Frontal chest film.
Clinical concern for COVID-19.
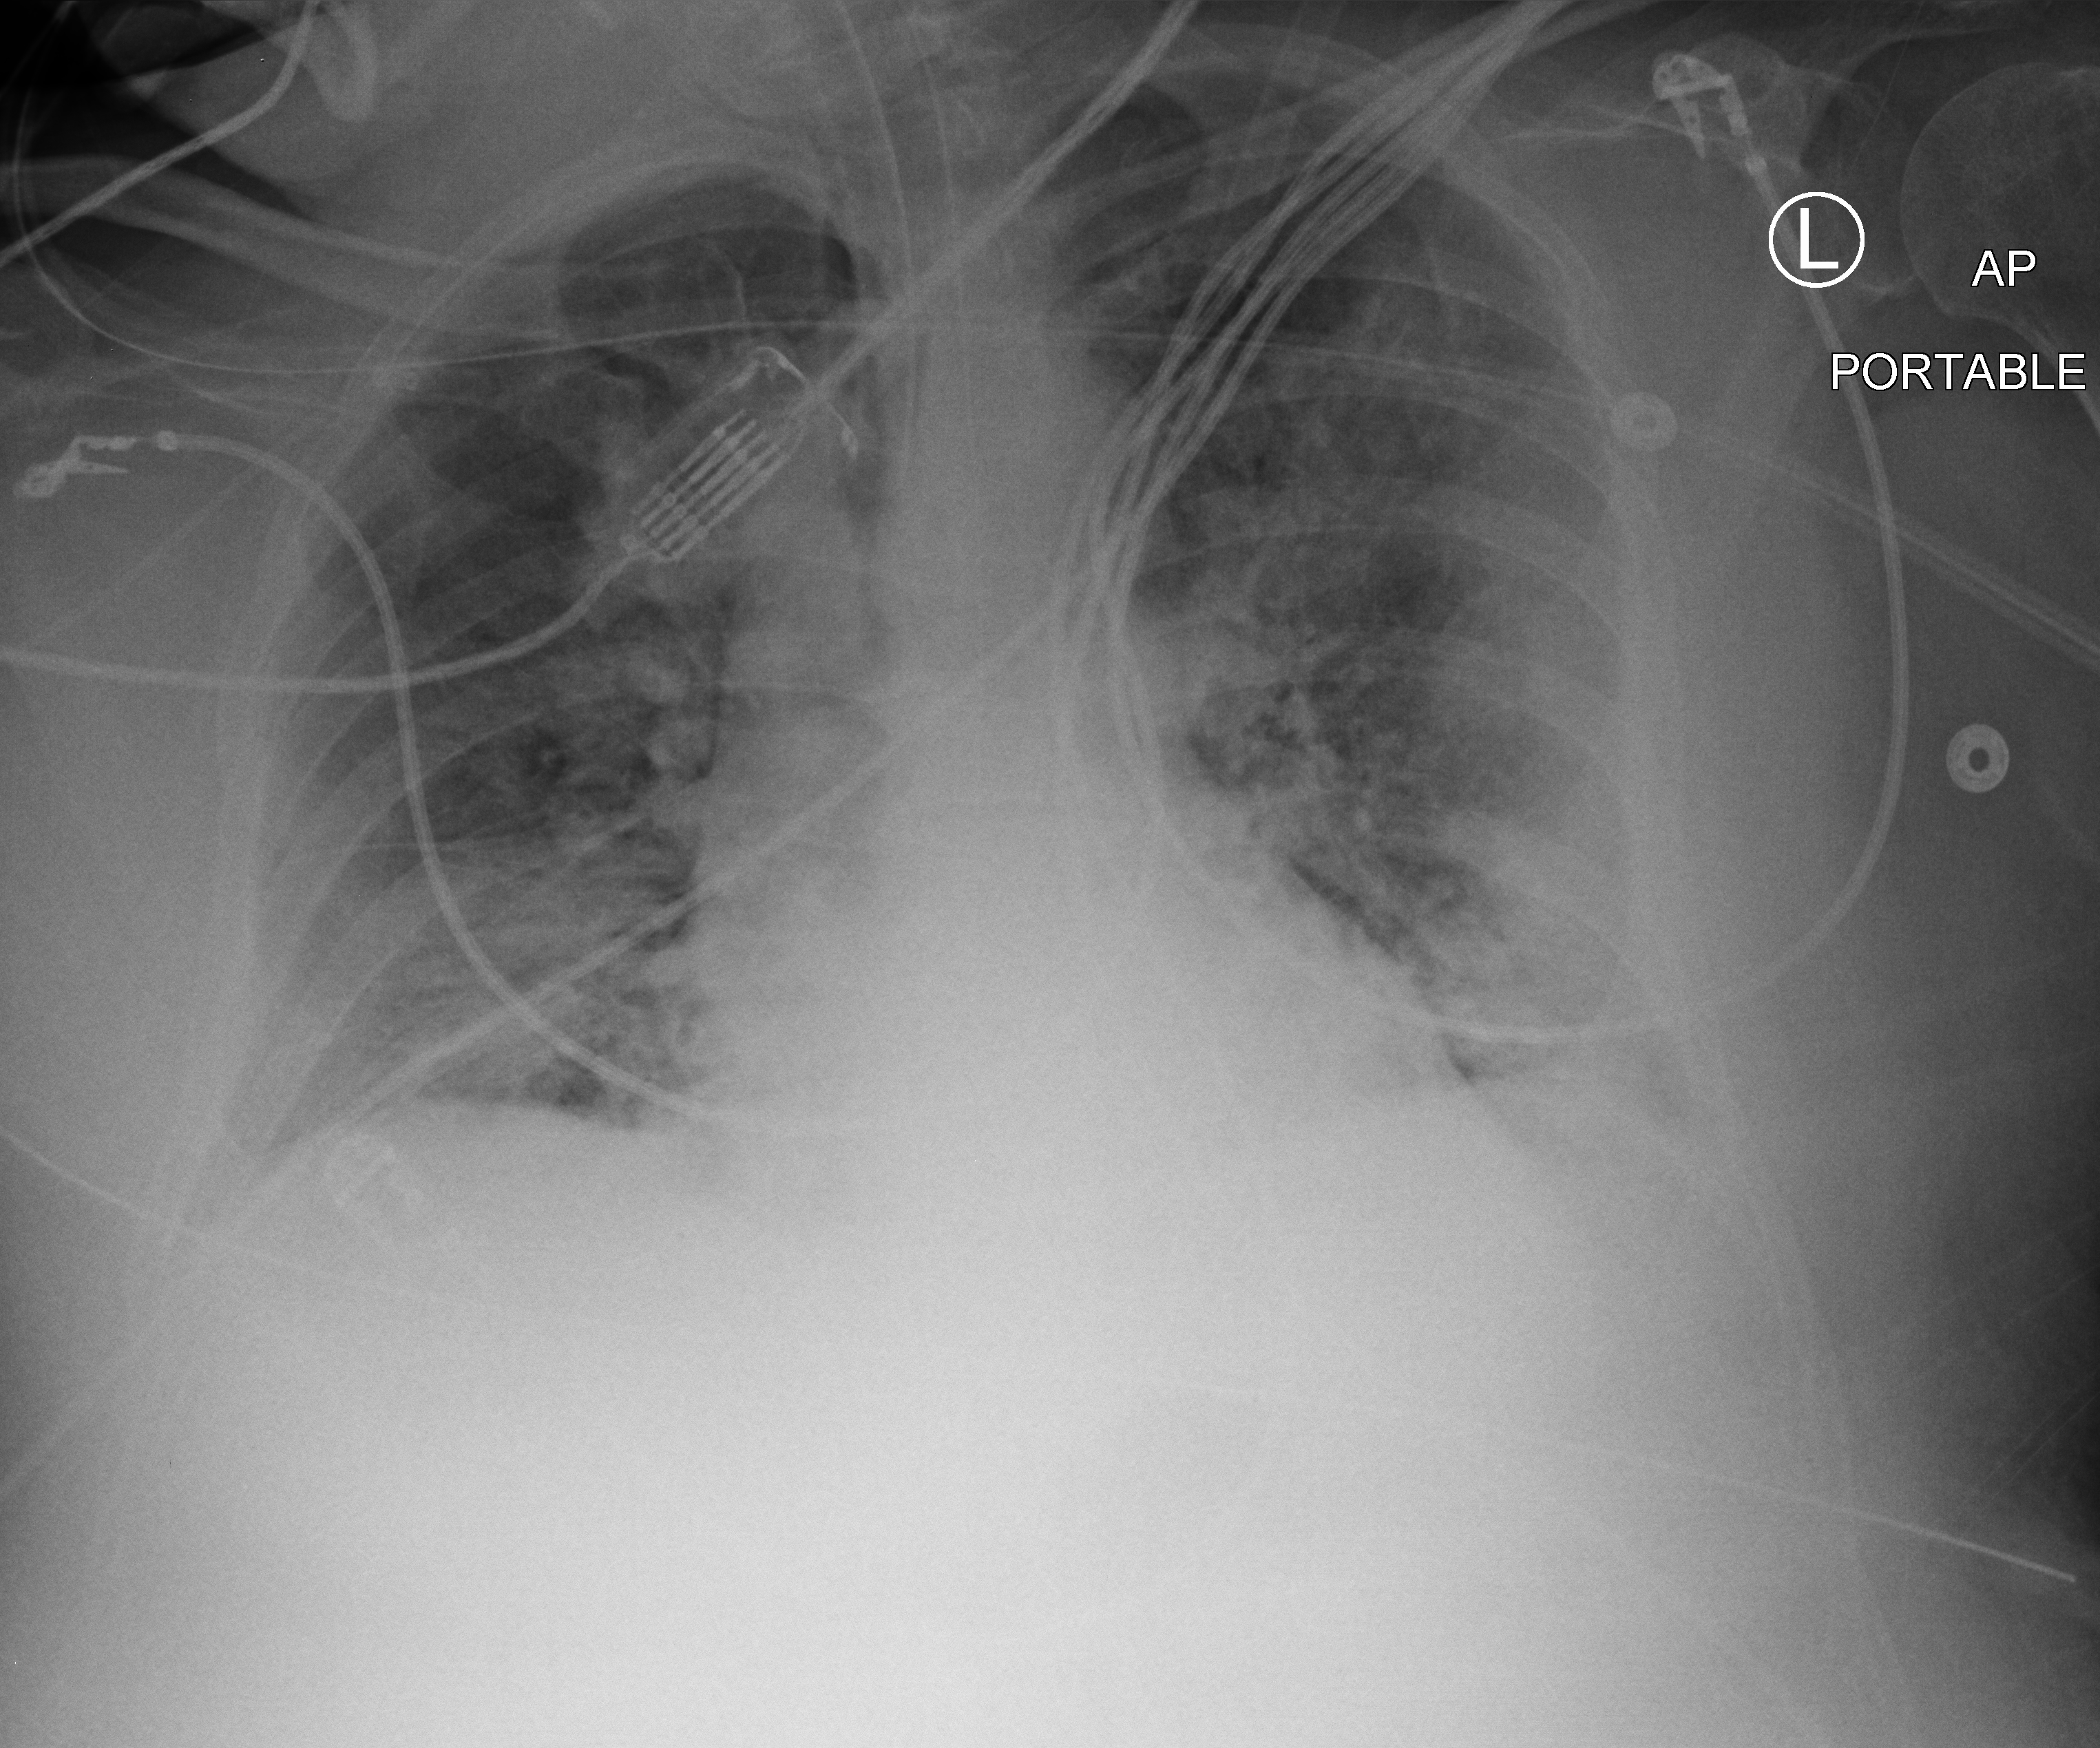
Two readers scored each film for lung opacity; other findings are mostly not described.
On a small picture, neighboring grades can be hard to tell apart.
Right lung: mixed opacity, mostly ground-glass, involving 25–75% (readers differ). Left lung: mixed opacity, mostly ground-glass, involving 25–75% (readers differ).